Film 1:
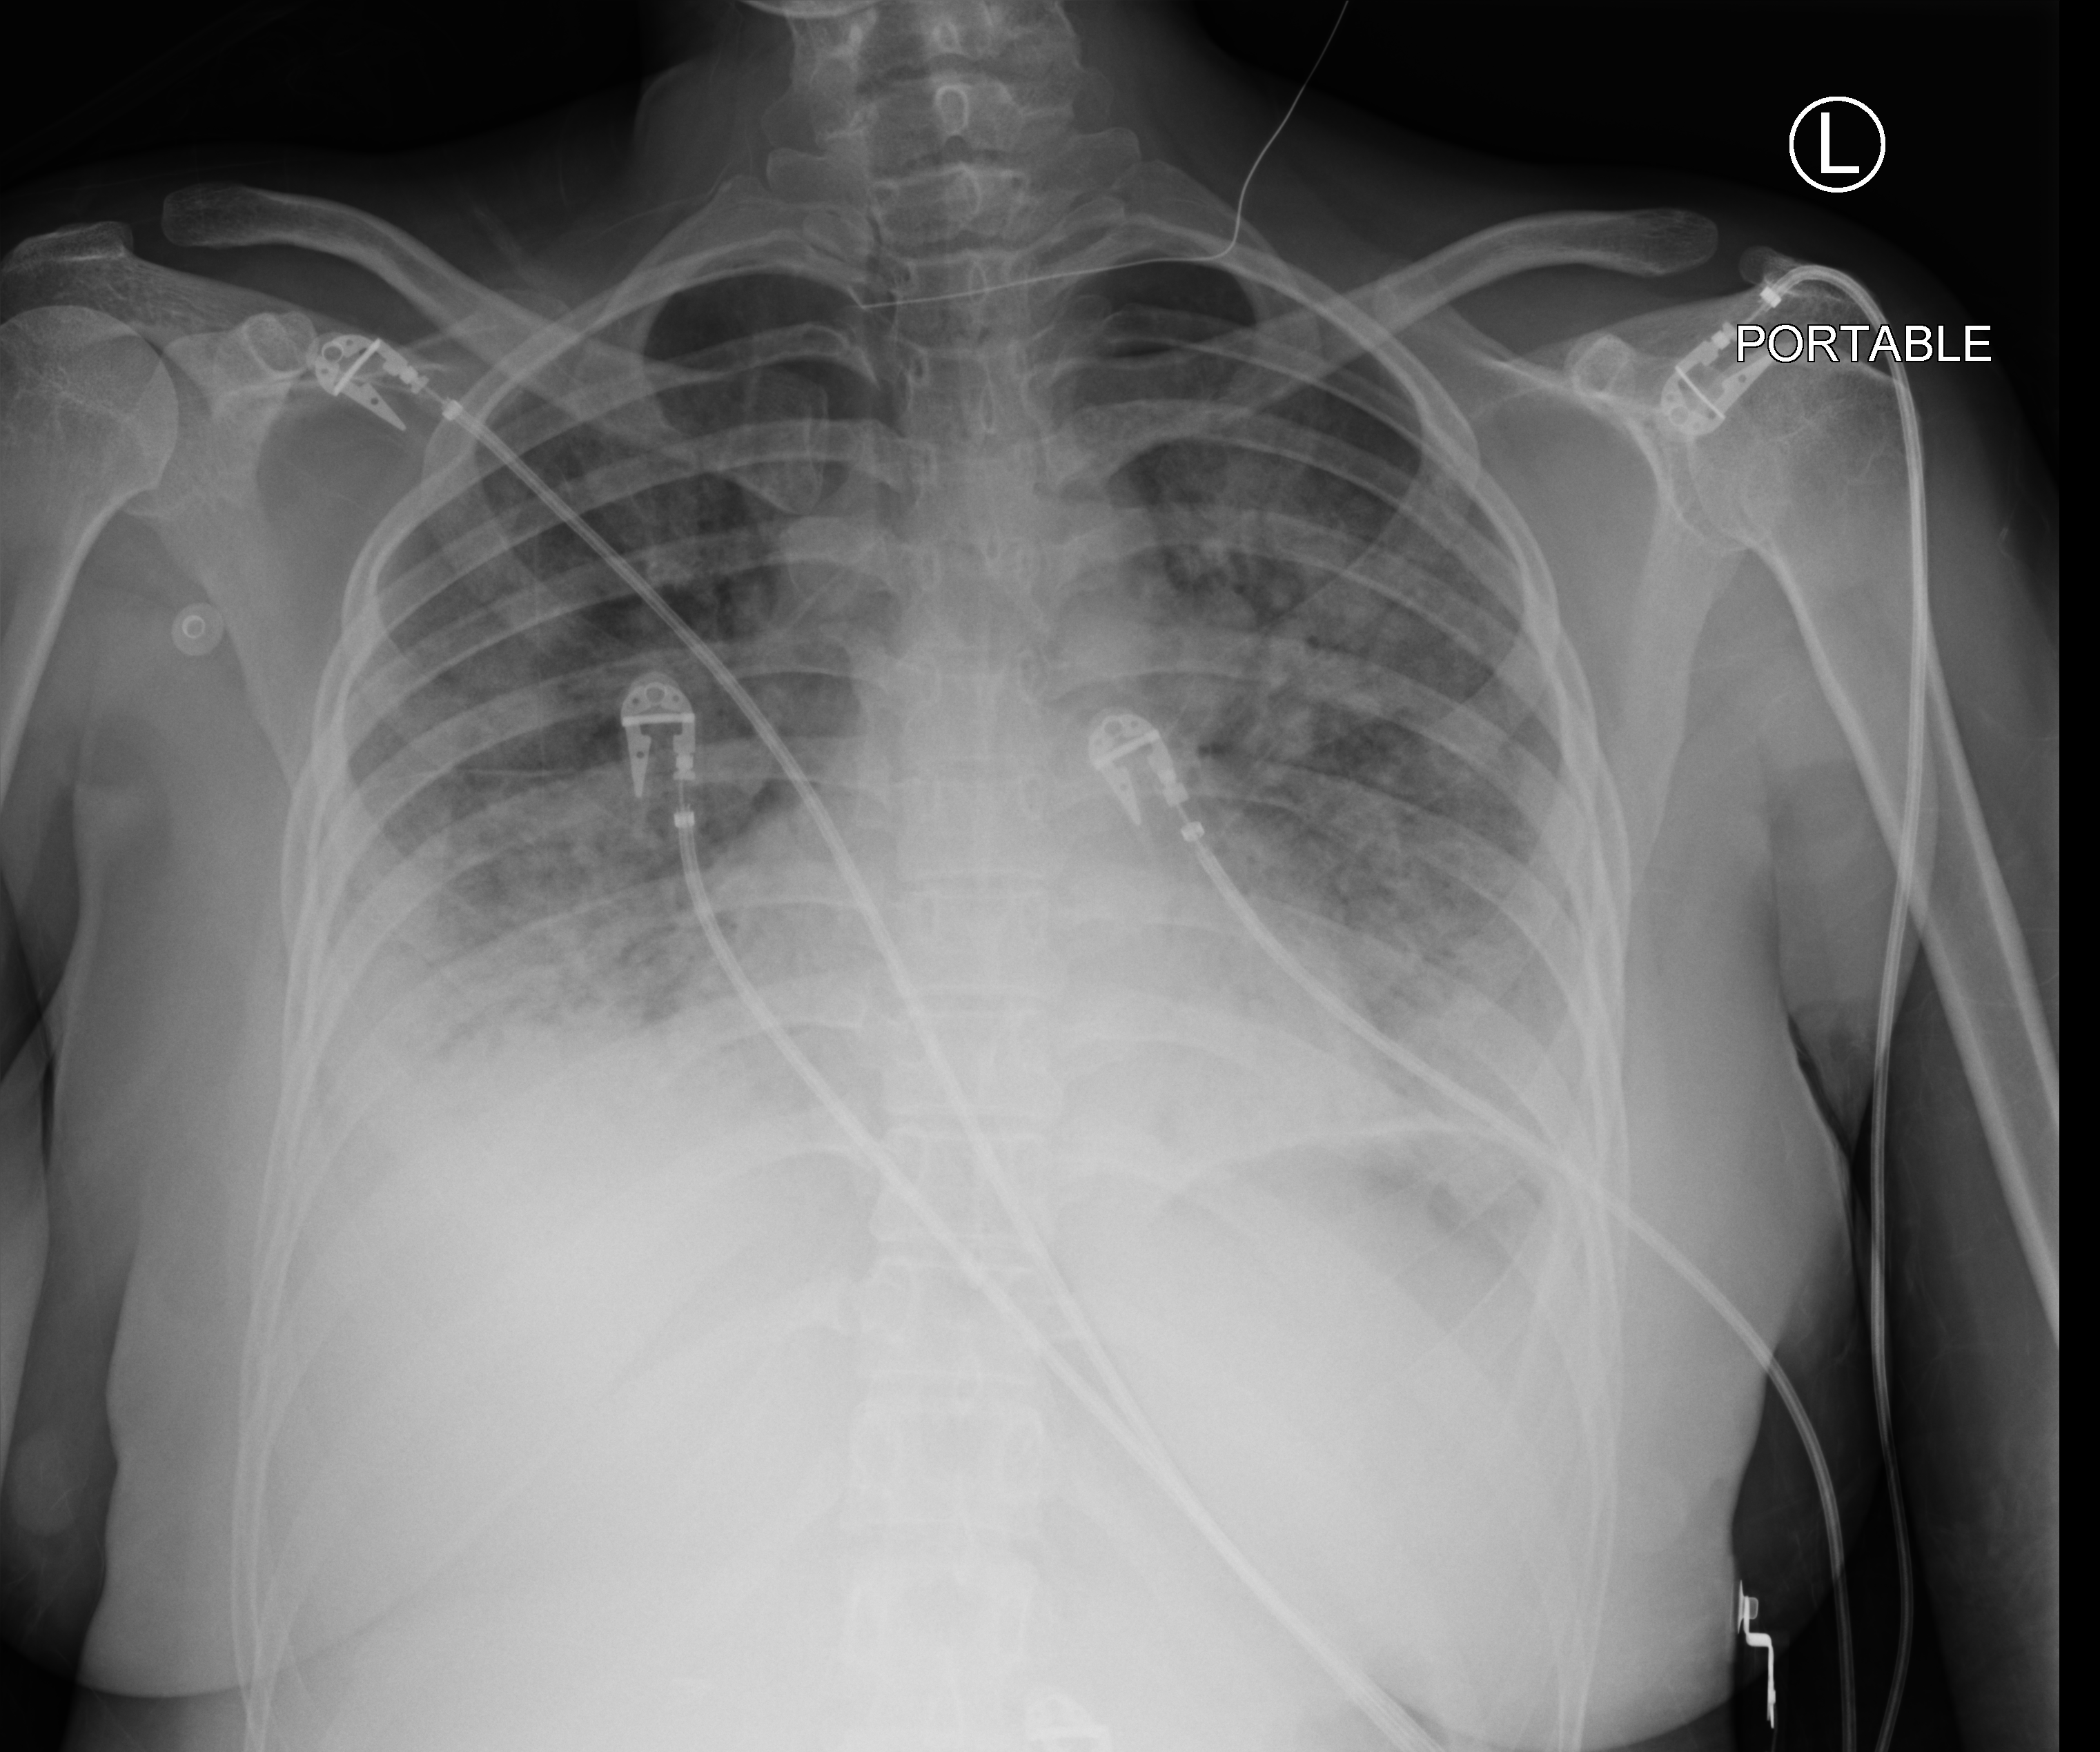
Chest X-ray, frontal view.
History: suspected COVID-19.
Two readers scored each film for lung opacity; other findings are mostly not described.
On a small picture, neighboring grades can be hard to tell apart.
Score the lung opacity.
Right lung: one reader saw mixed opacity, mostly consolidation, involving 51–75%; the other saw mixed opacity, mostly ground-glass, involving 51–75%. Left lung: one reader saw mixed opacity, mostly consolidation, involving 51–75%; the other saw mixed opacity, mostly ground-glass, involving 51–75%.
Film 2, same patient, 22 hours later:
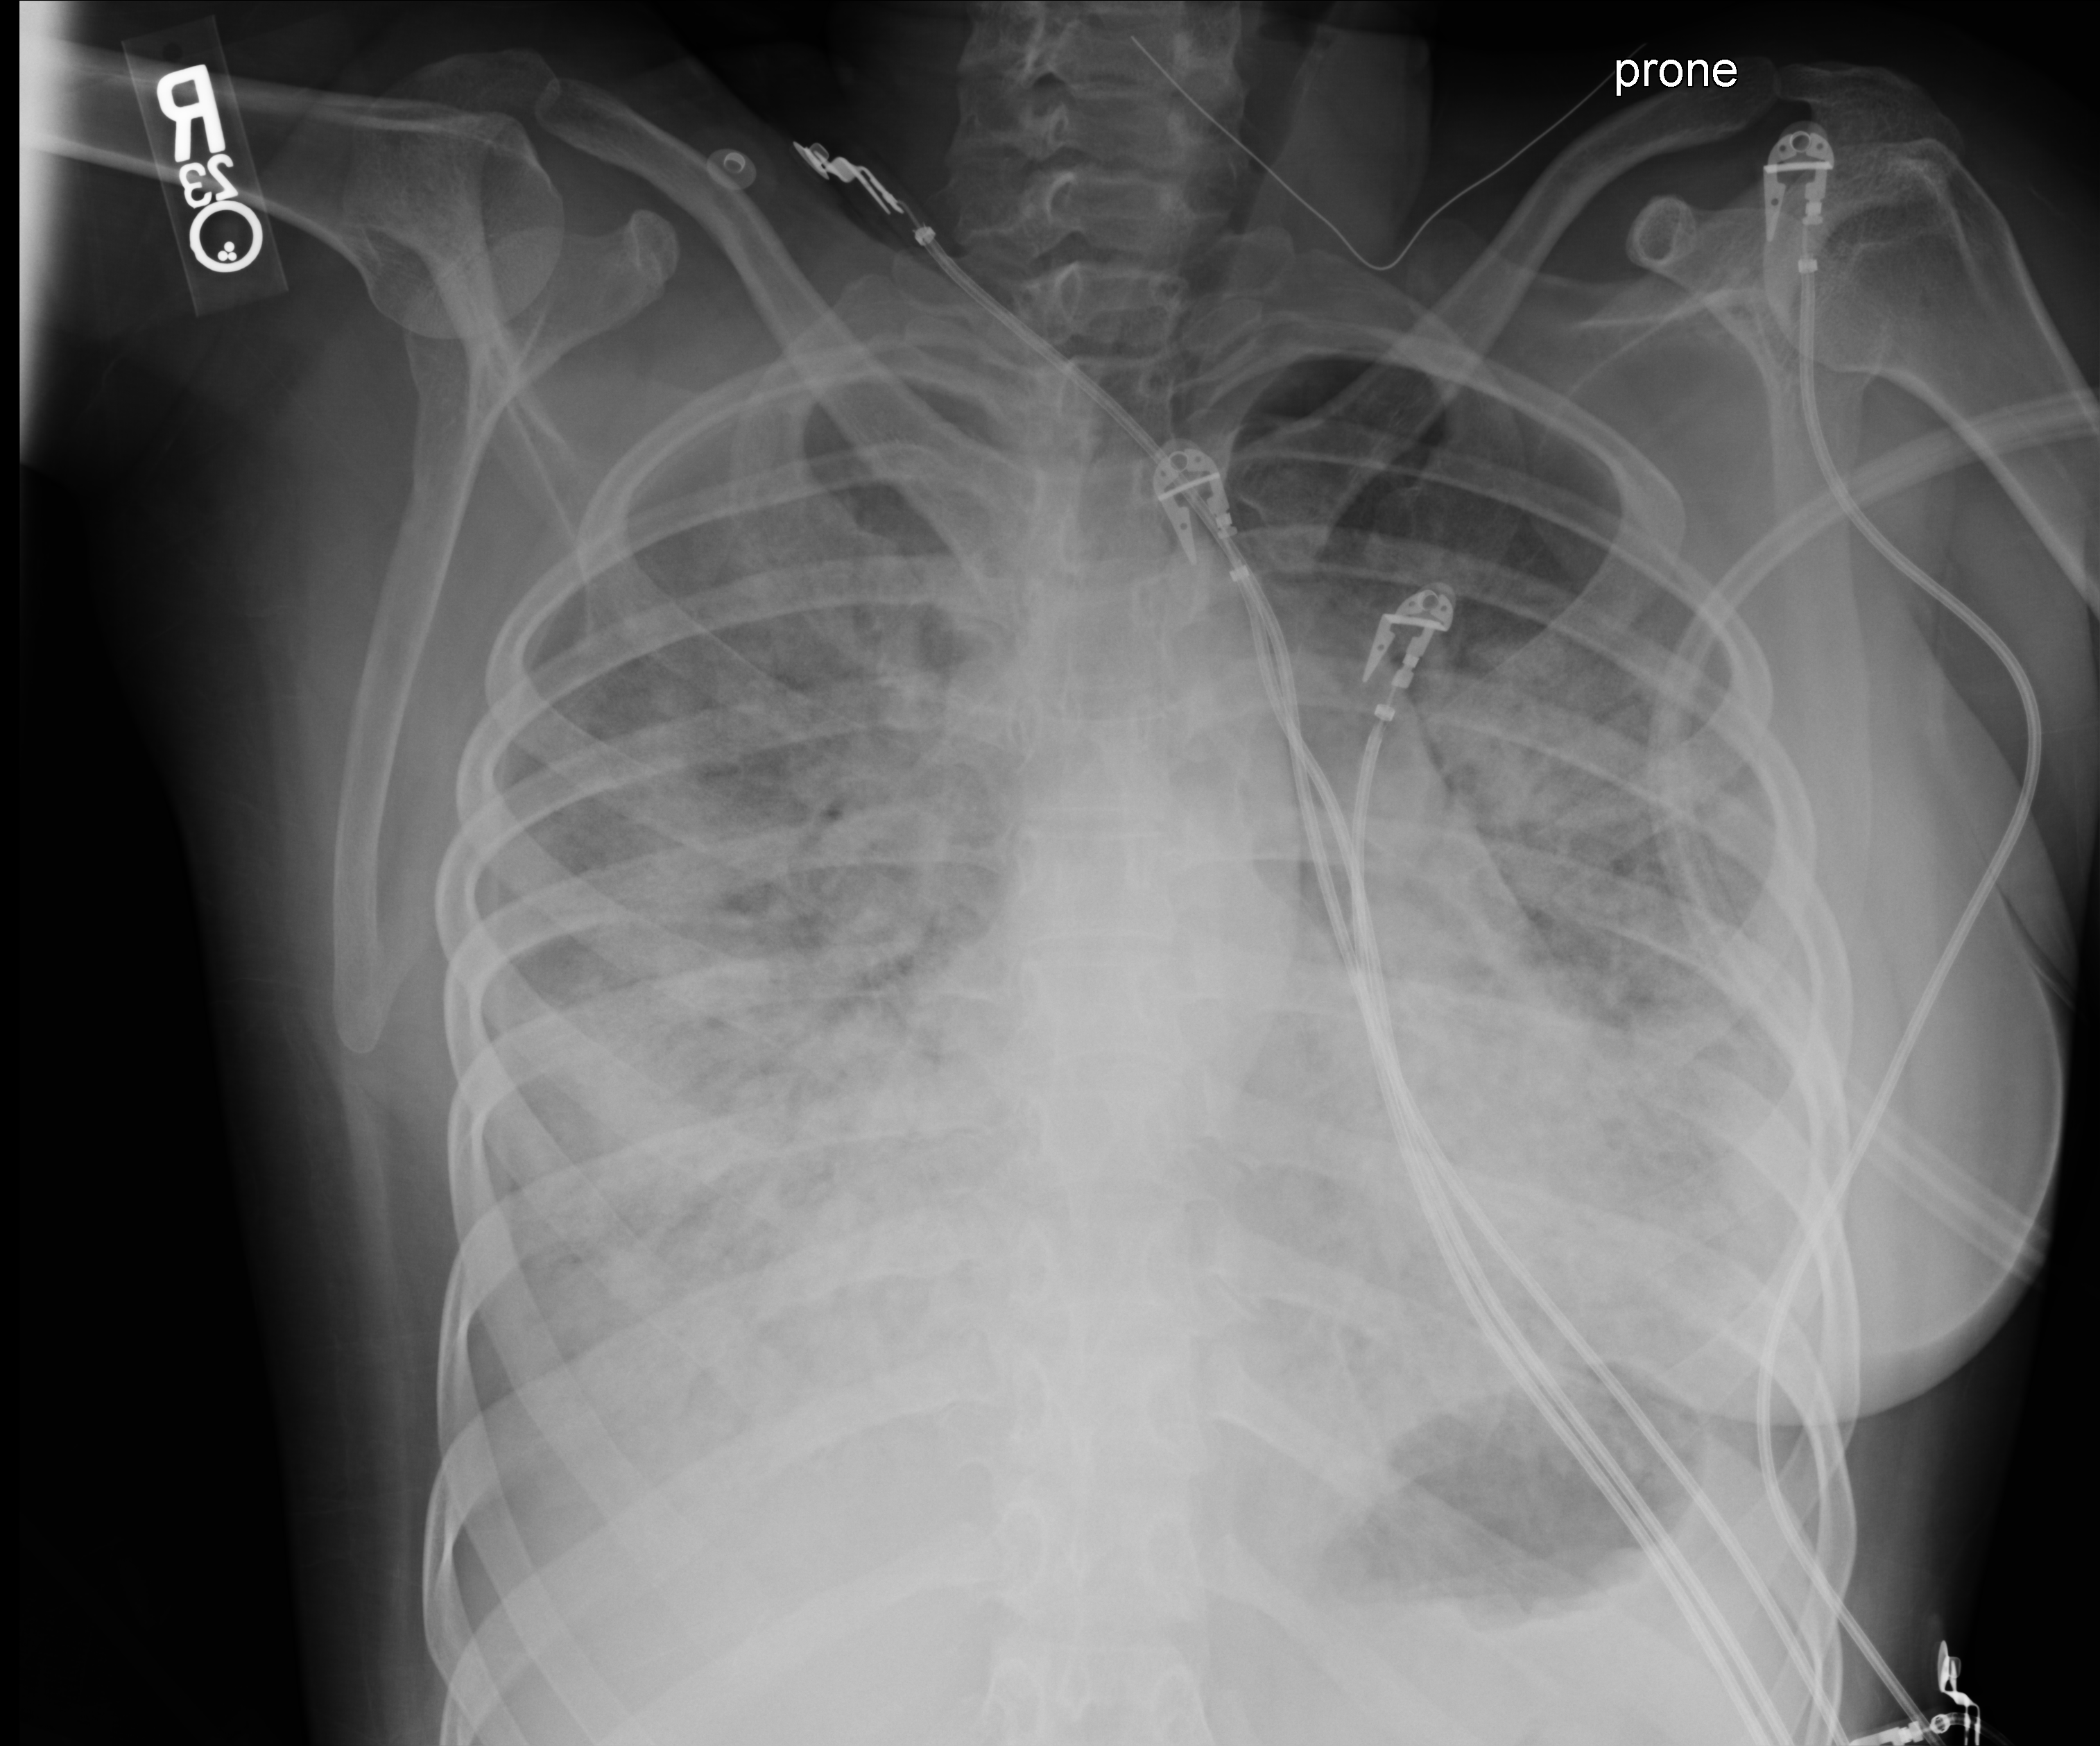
Right lung: mixed opacity, mostly consolidation, involving over 75%. Left lung: mixed opacity, mostly consolidation, involving 51–75%.
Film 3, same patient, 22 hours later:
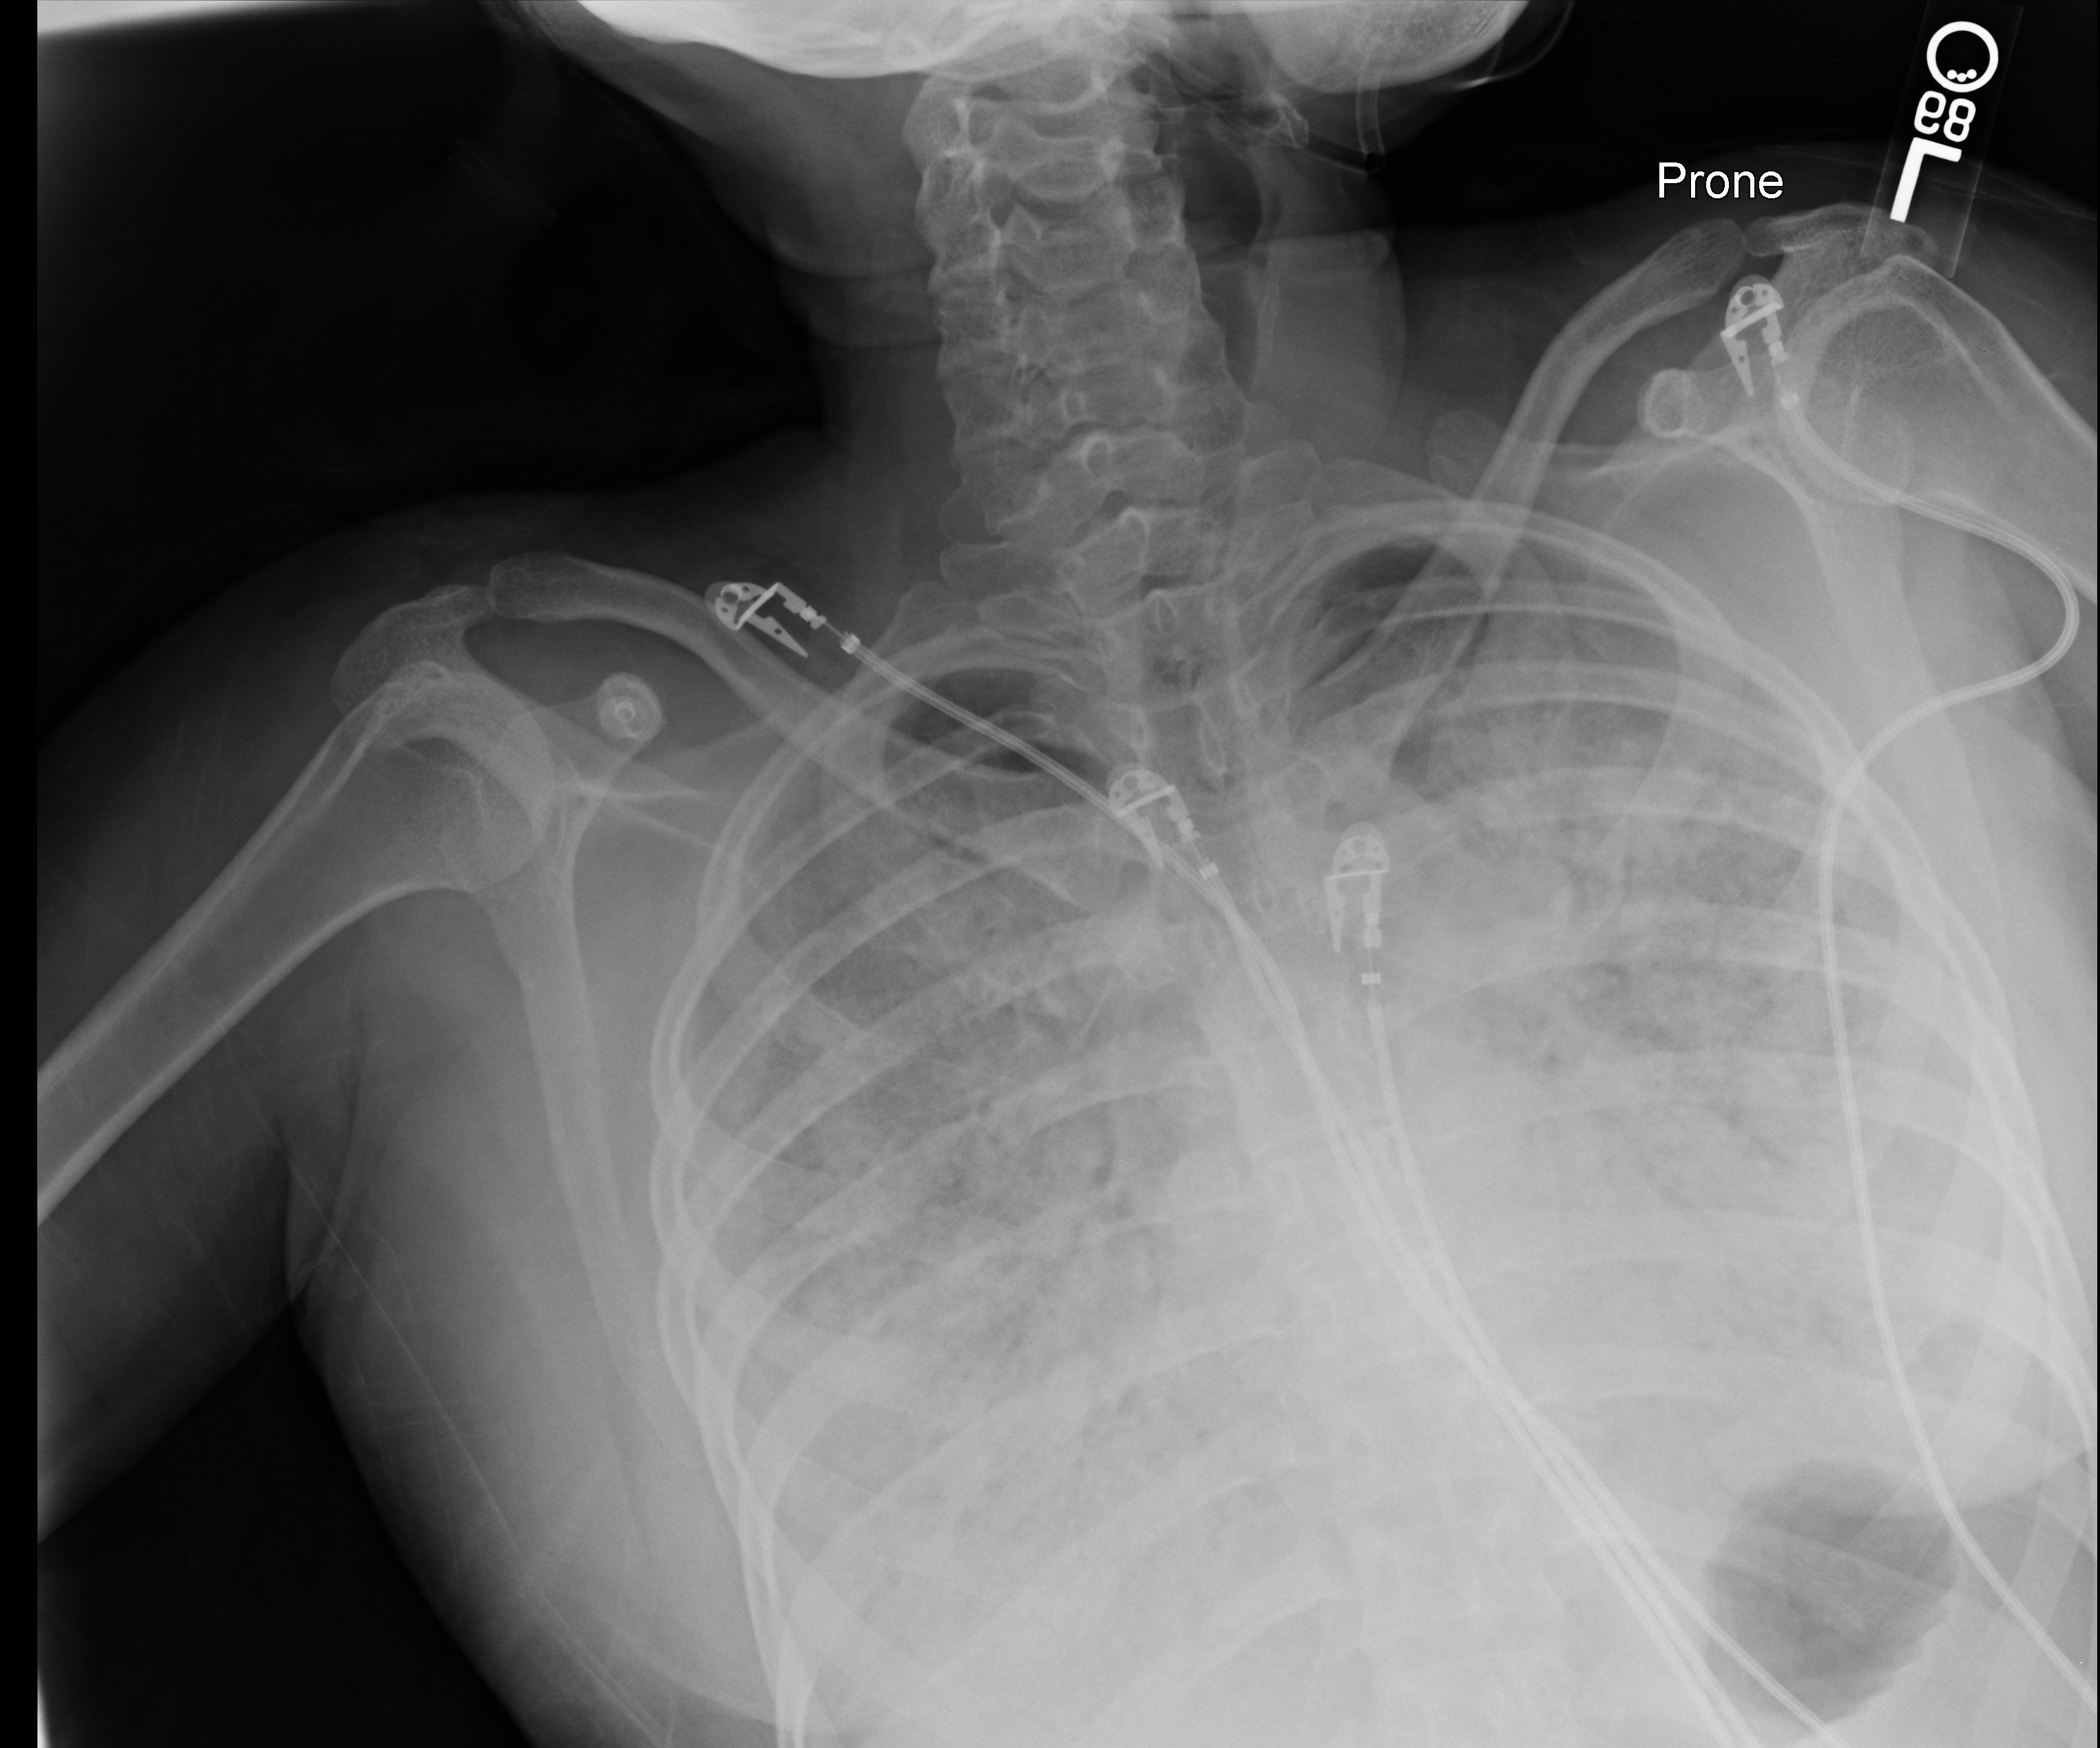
Right lung: the densest grade of opacity (grade 4, white-out), involving over 75%. Left lung: the densest grade of opacity (grade 4, white-out), involving over 75%.
Mean total extent rose from 6 of 8 on the first film to 8 on the last.